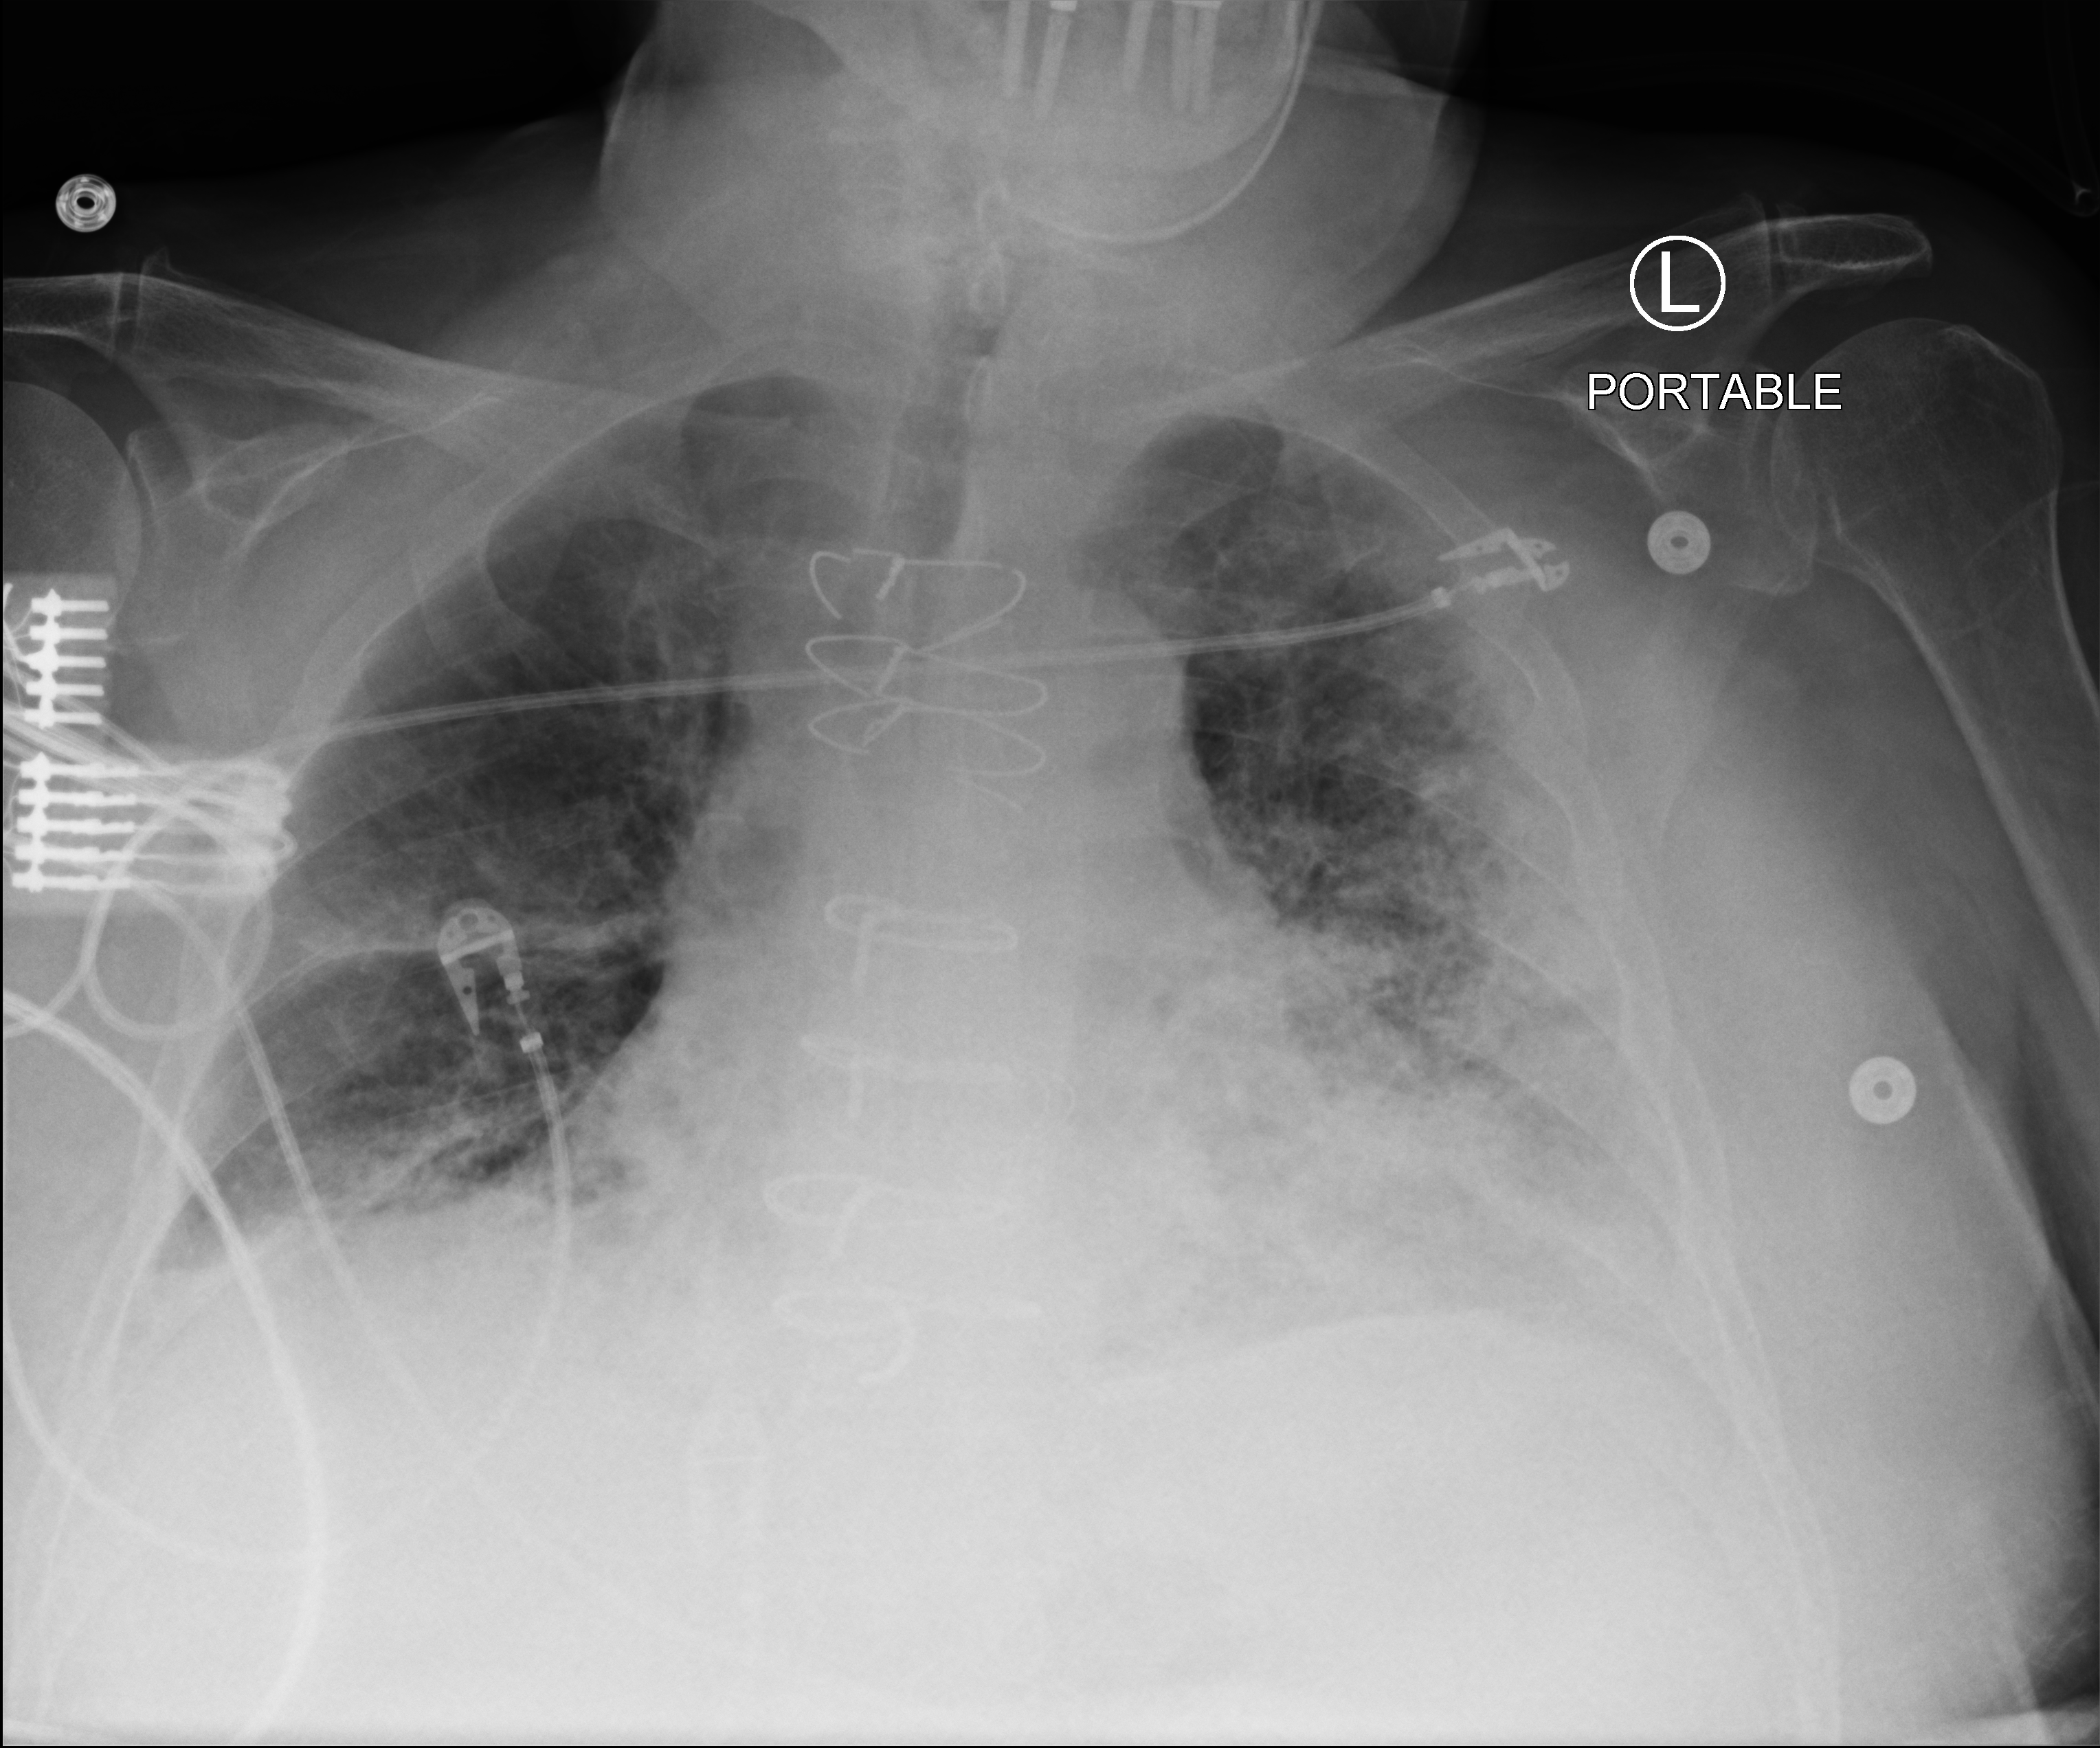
Chest X-ray, frontal view.
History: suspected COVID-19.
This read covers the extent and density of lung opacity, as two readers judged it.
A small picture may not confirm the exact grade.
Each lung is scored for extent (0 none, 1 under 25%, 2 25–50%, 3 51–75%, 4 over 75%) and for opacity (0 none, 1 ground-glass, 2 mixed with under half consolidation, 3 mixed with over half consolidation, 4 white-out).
Reader 1: extent right 2, left 3 (total 5); opacity right 2, left 3 (total 5).
Reader 2: extent right 2, left 3 (total 5); opacity right 3, left 3 (total 6).